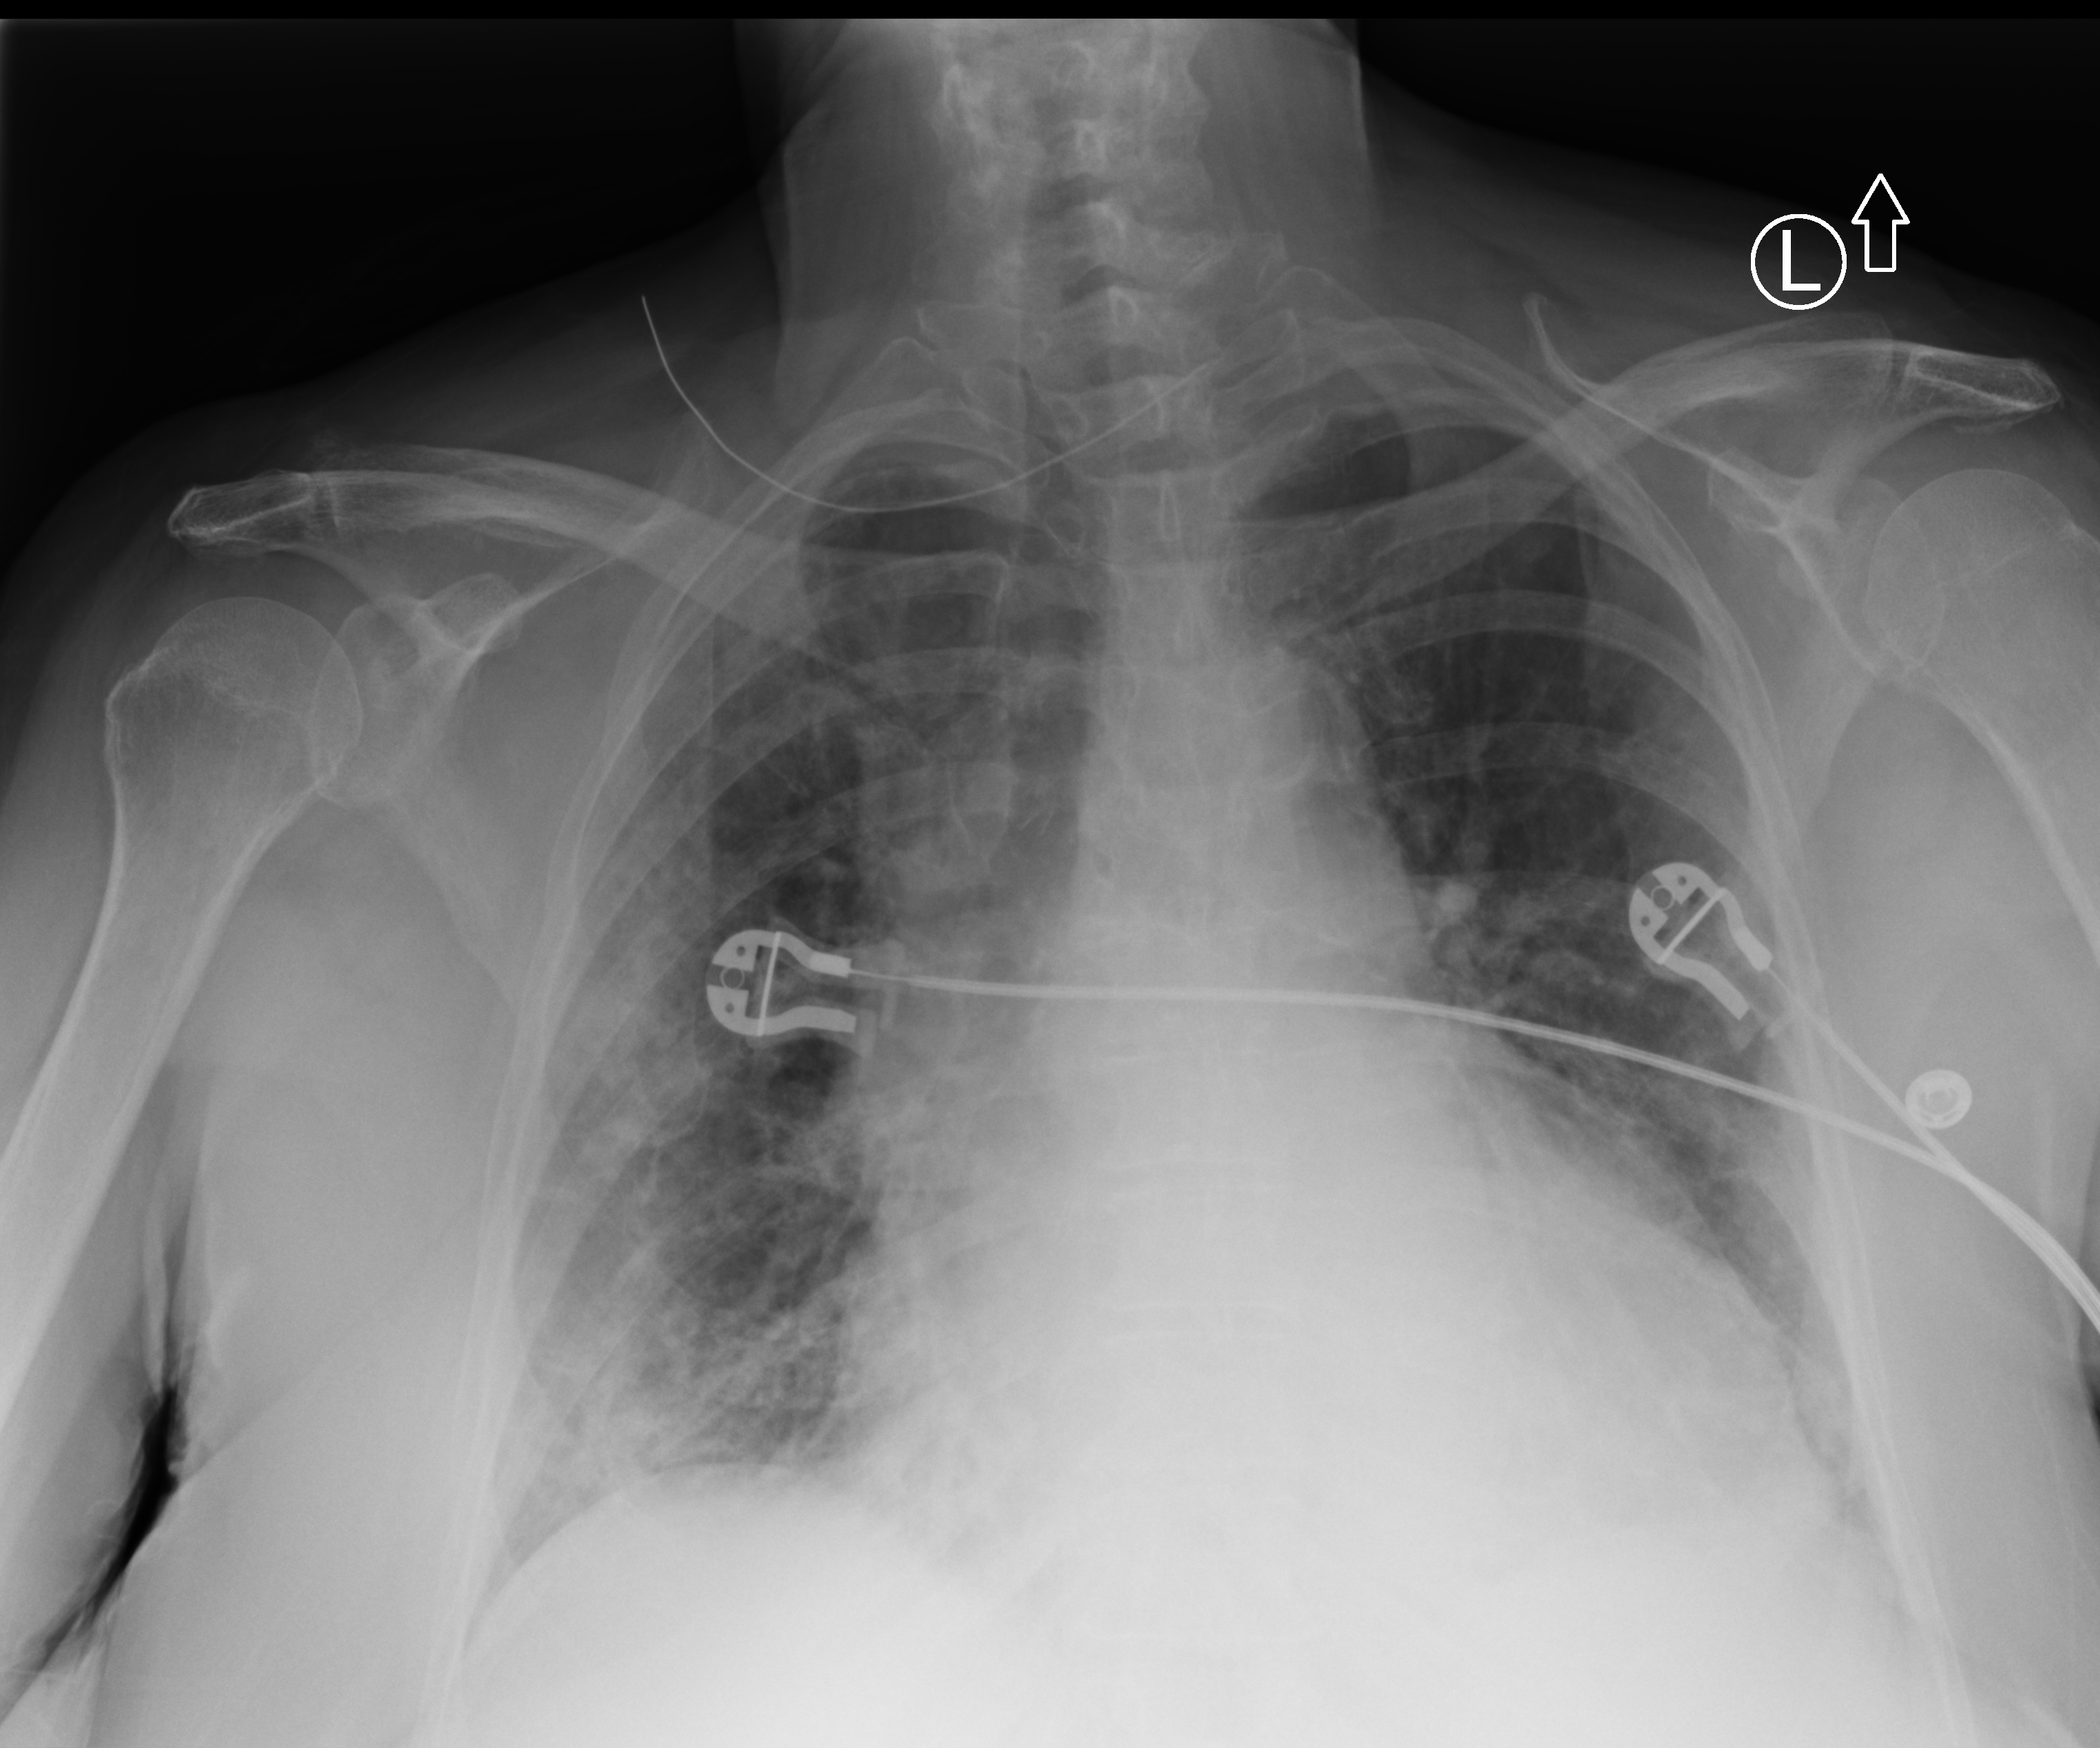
Frontal chest film.
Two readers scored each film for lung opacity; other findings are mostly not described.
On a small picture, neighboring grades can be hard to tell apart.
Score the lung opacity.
Right lung: mixed opacity, mostly ground-glass, involving 51–75%. Left lung: one reader saw ground-glass opacity, involving 25–50%; the other saw mixed opacity, mostly ground-glass, involving 25–50%.